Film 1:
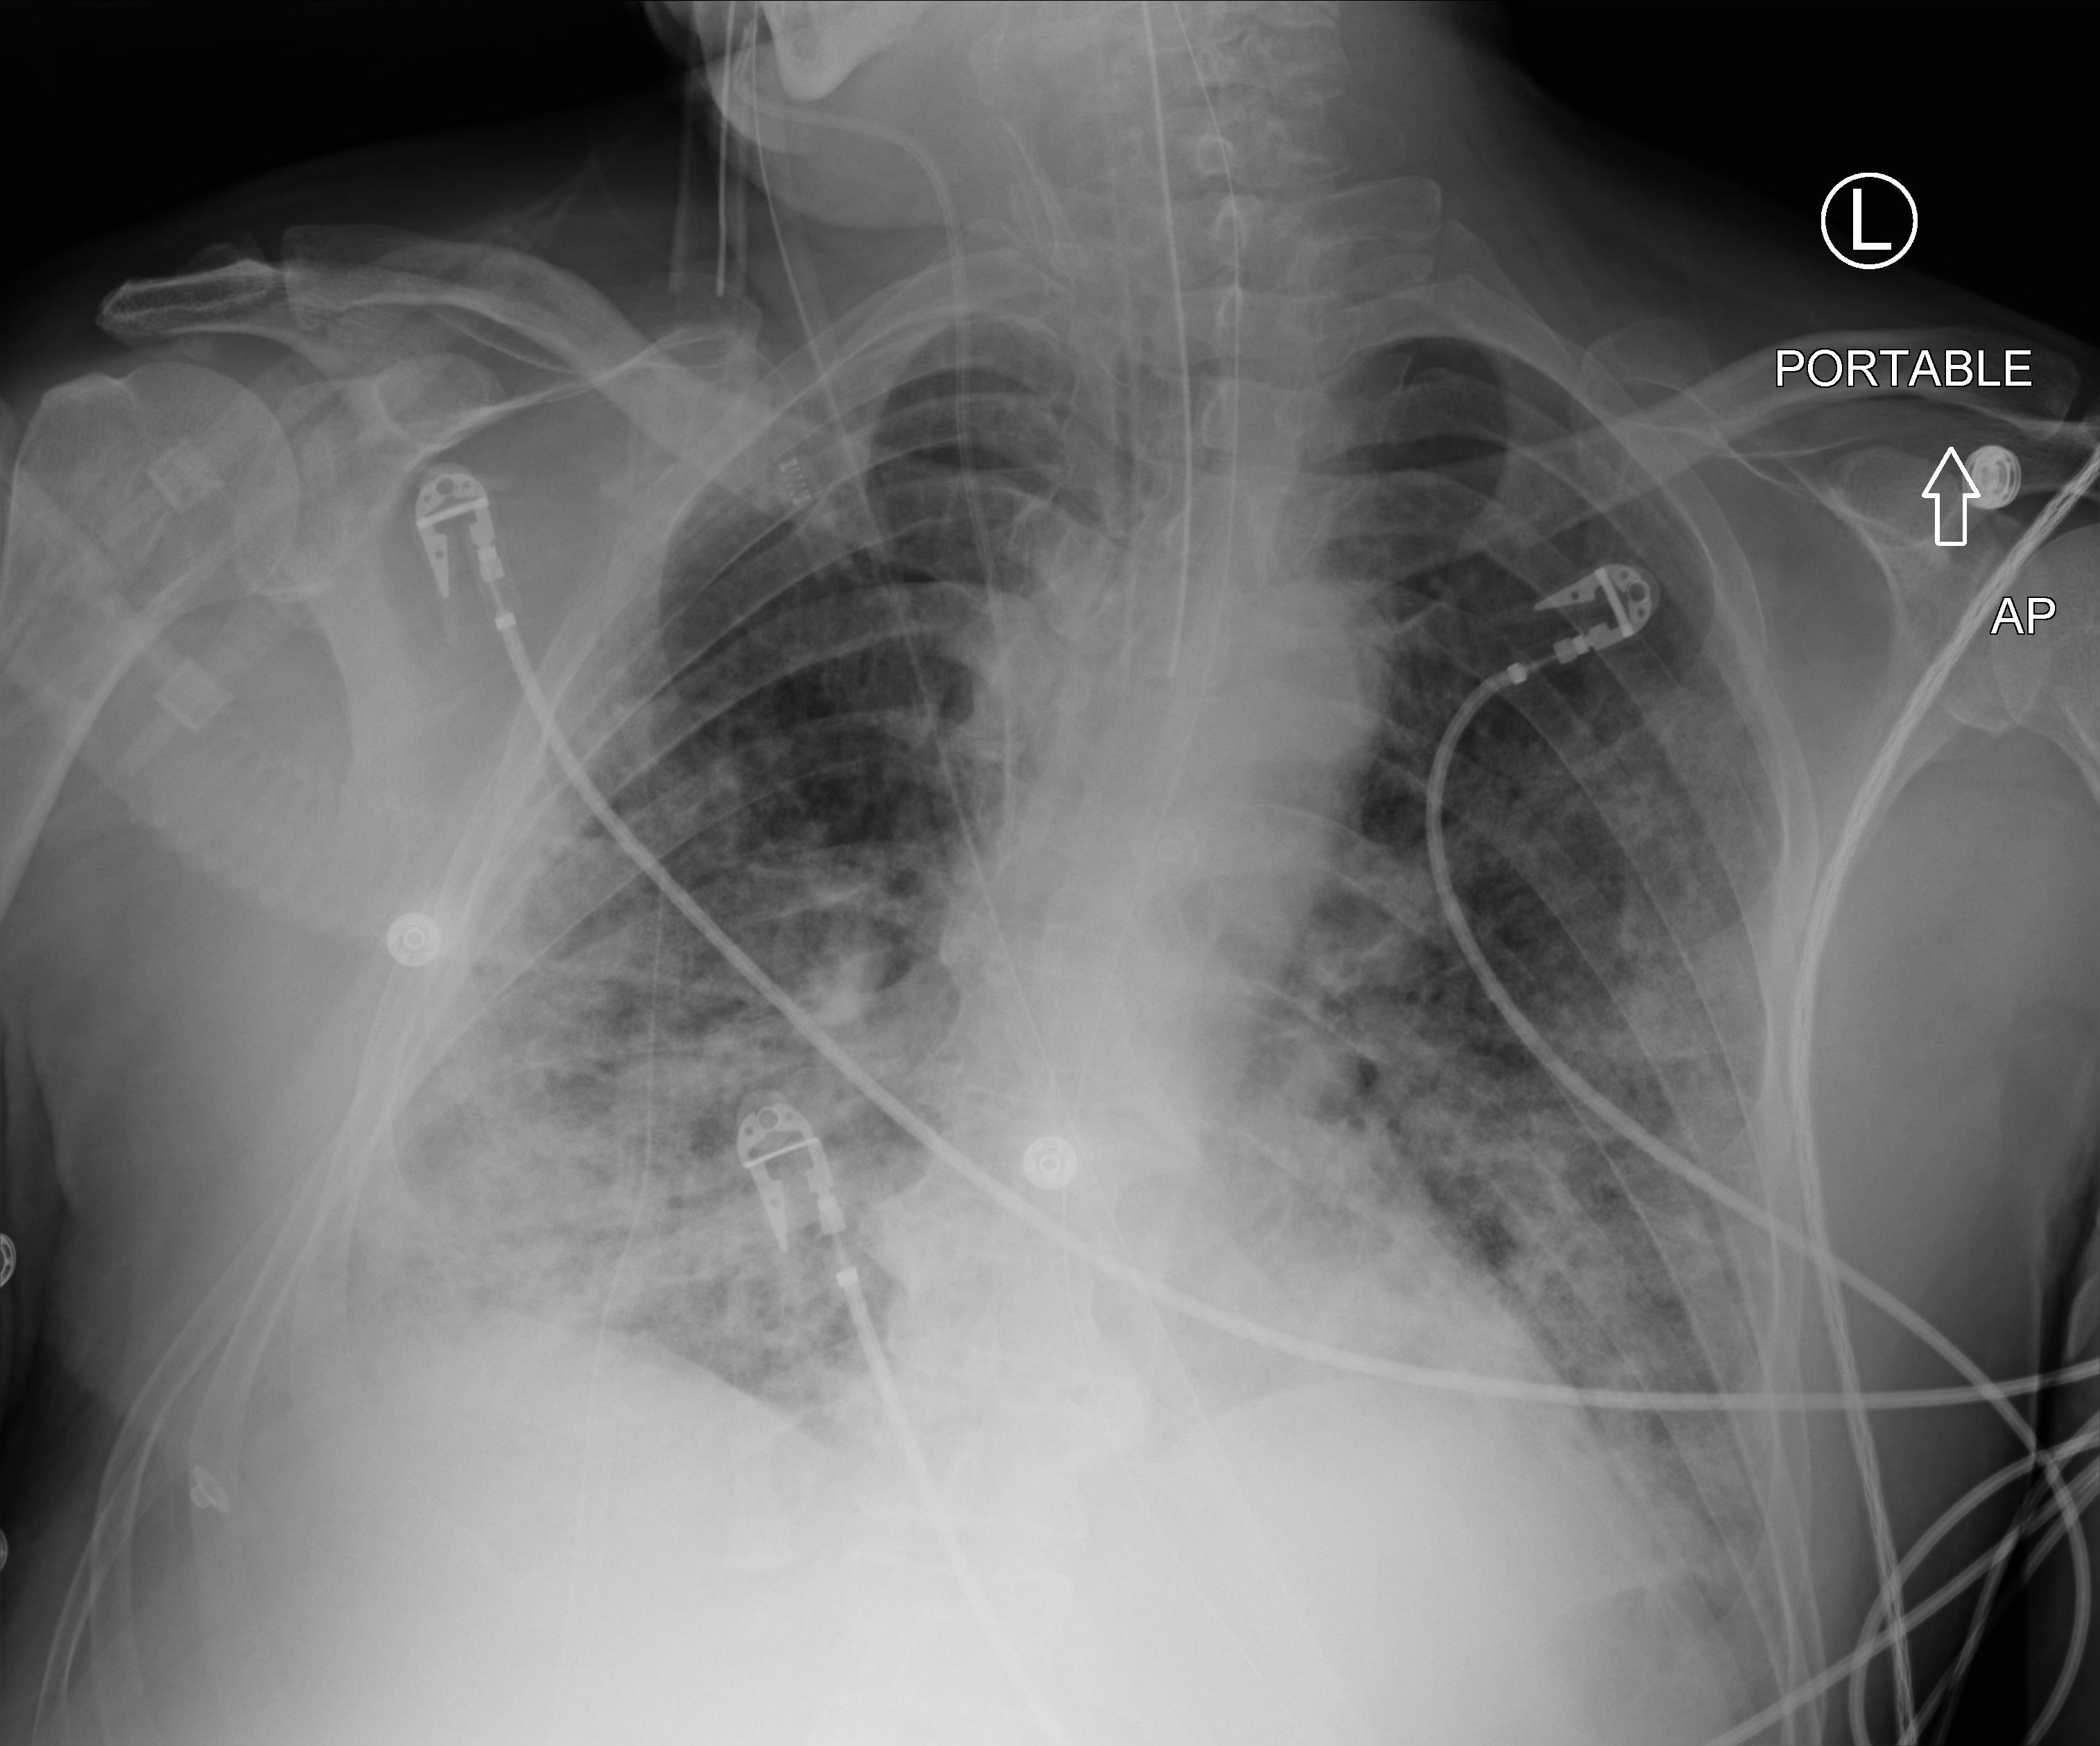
Frontal chest film.
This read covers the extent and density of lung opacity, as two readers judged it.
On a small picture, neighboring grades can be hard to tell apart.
Right lung: mixed opacity, mostly consolidation, involving 51–75%. Left lung: one reader saw mixed opacity, mostly consolidation, involving over 75%; the other saw mixed opacity, mostly ground-glass, involving 51–75%.
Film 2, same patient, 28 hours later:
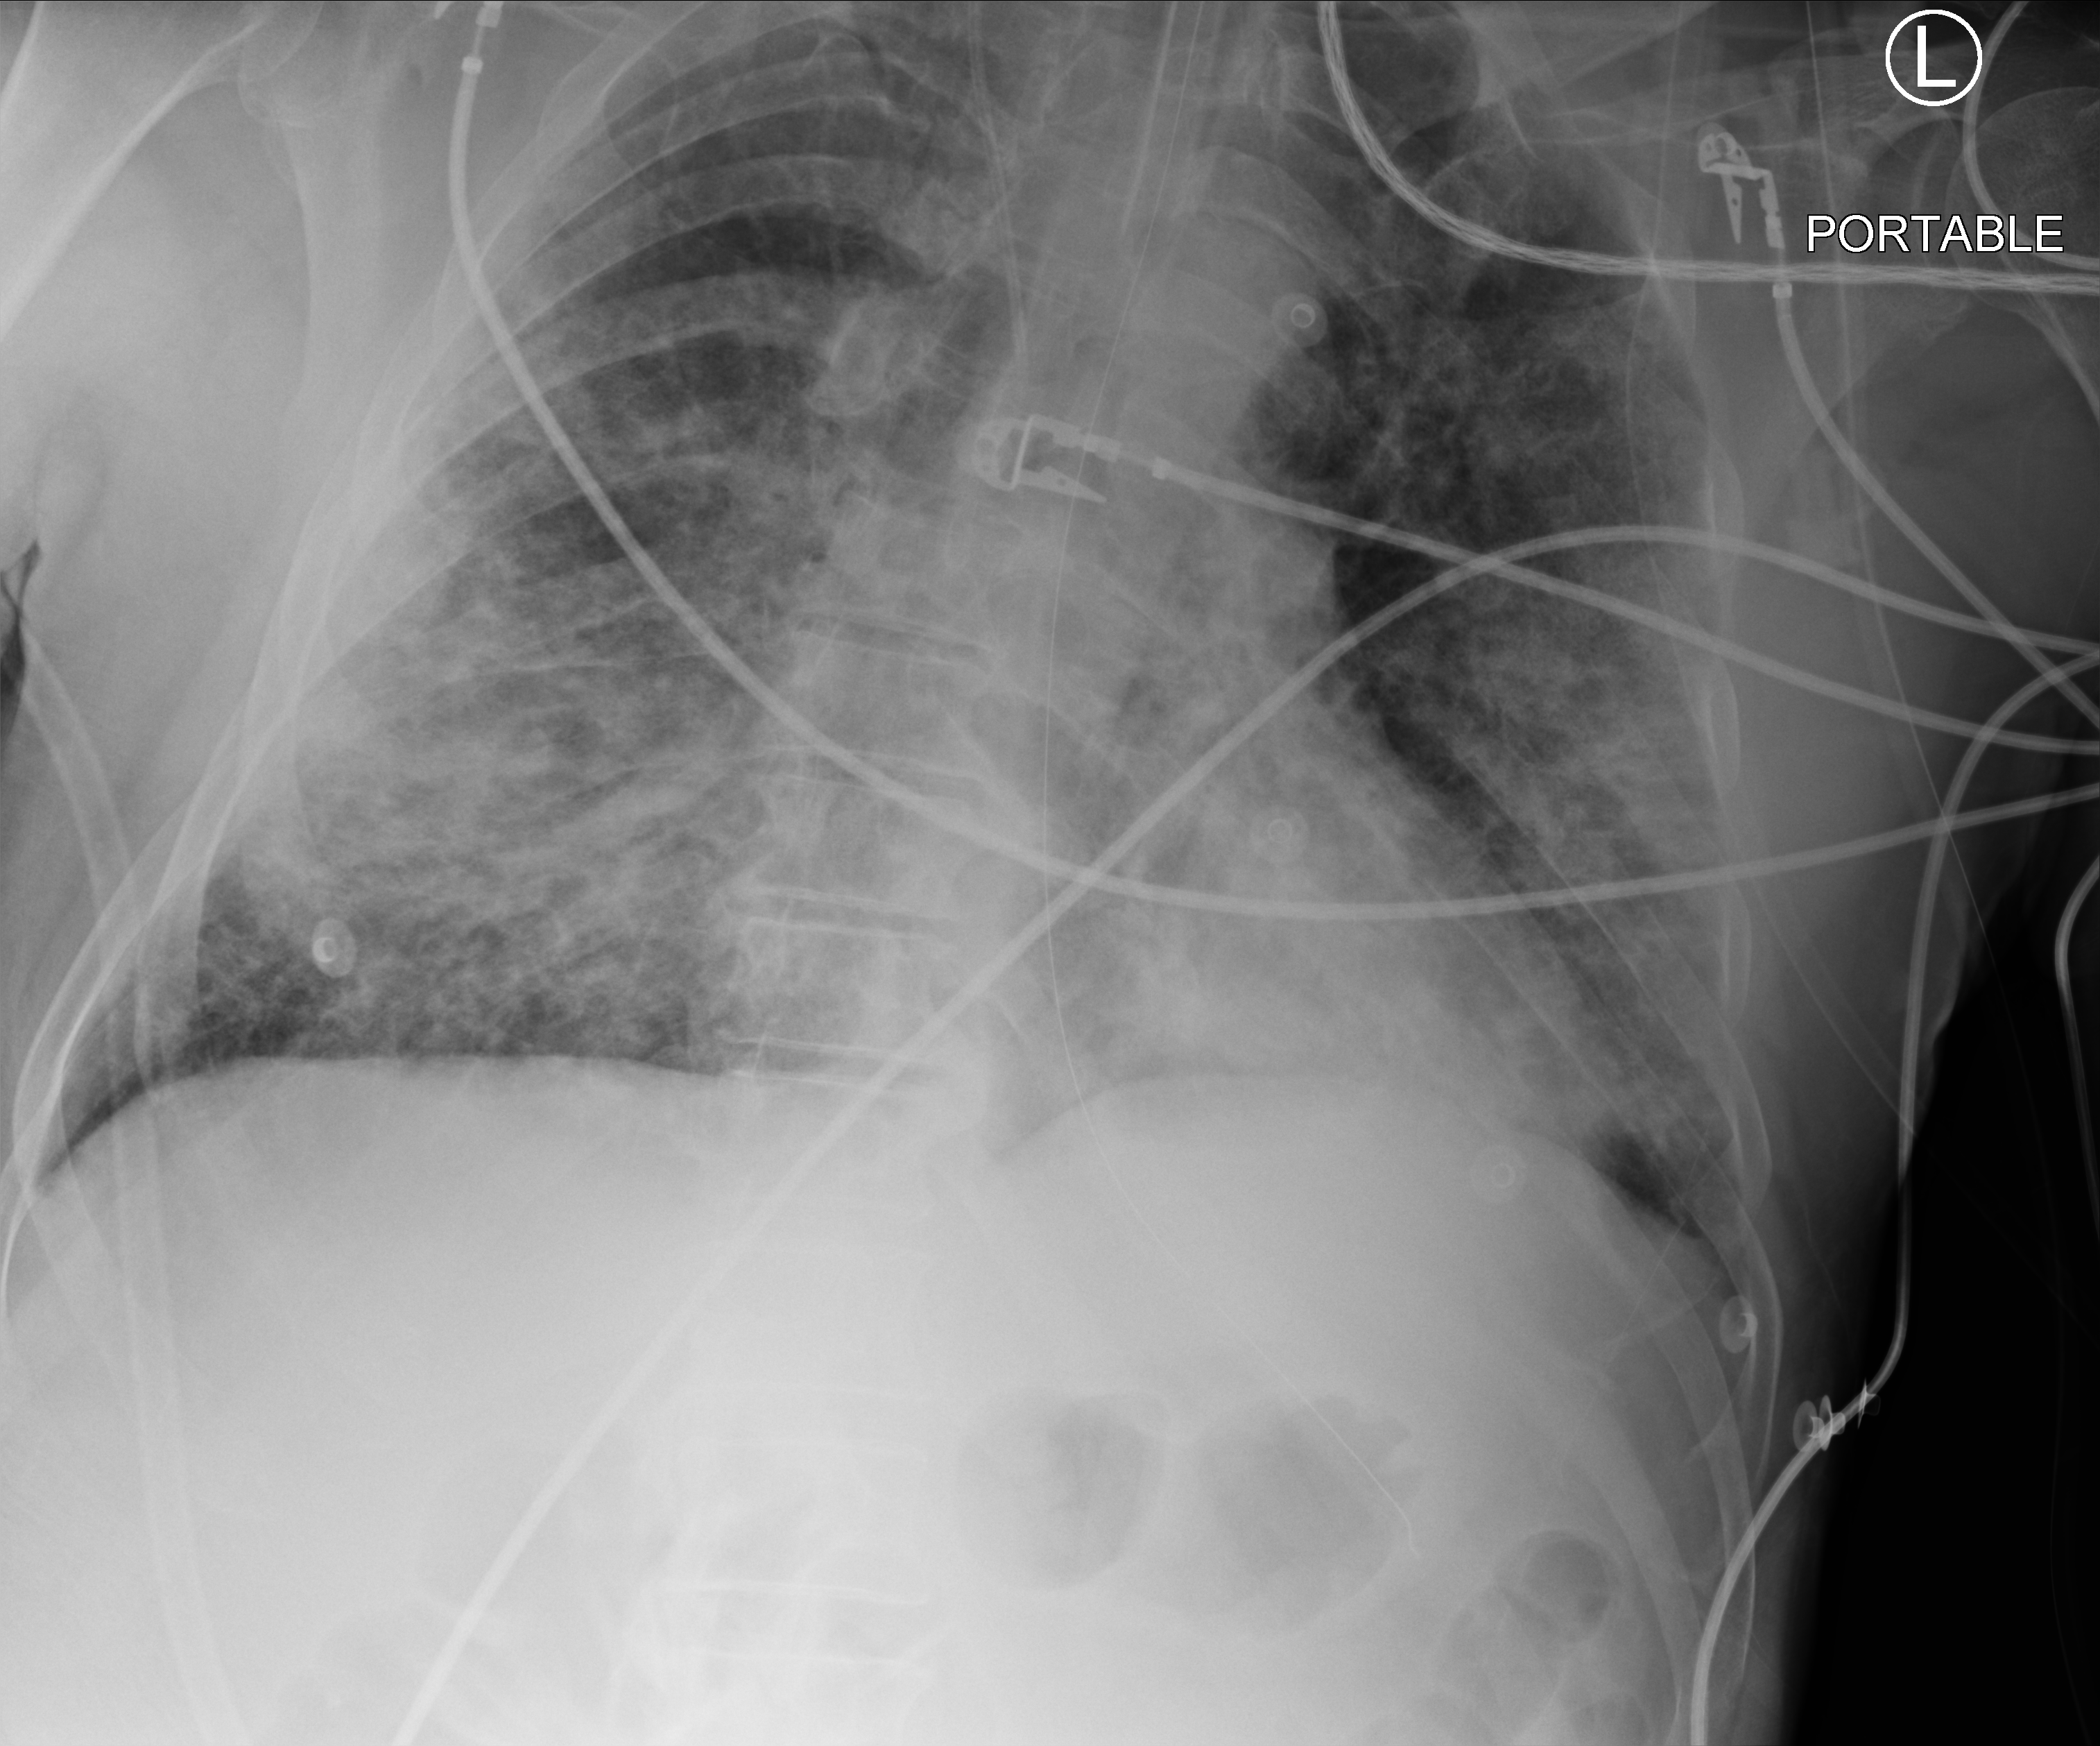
Right lung: mixed opacity, mostly consolidation, involving 51–100% (readers differ). Left lung: one reader saw mixed opacity, mostly consolidation, involving 51–75%; the other saw mixed opacity, mostly ground-glass, involving over 75%.
Mean total extent rose from 6.5 of 8 on the first film to 7 on the last.